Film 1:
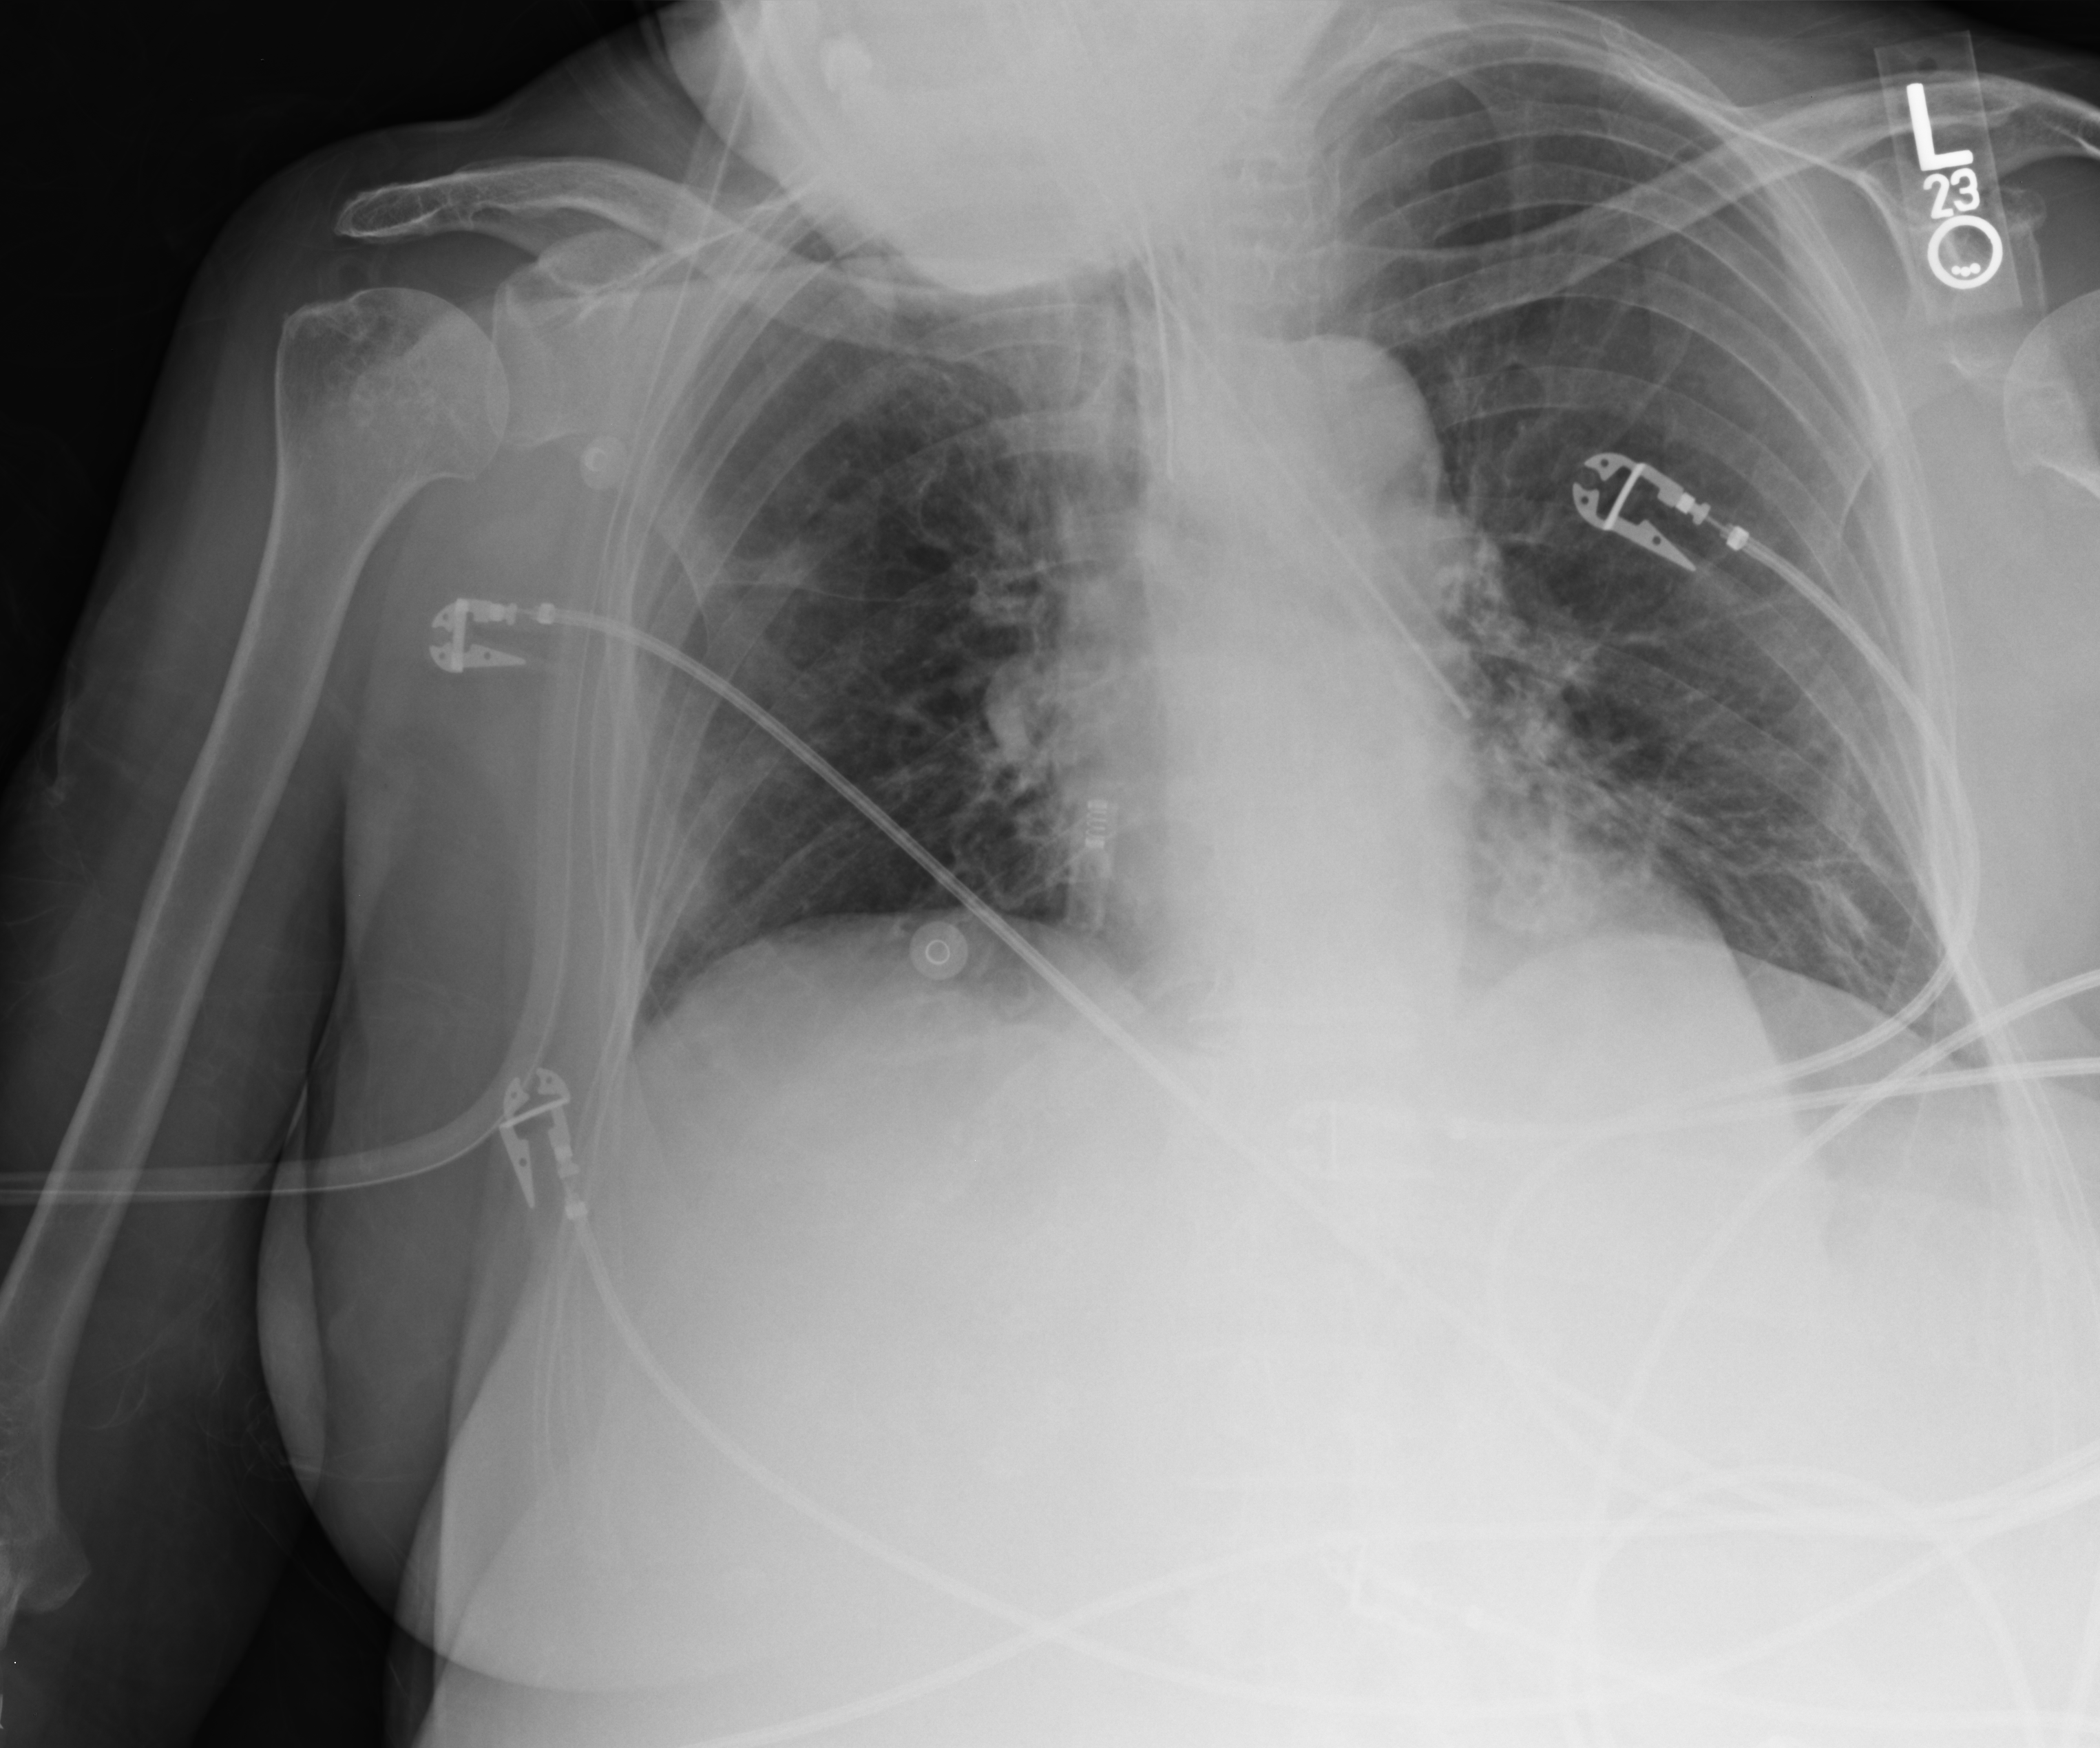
Frontal chest radiograph.
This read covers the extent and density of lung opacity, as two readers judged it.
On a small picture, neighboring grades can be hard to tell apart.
Right lung: clear to one reader; ground-glass opacity involving under 25% to the other. Left lung: one reader saw ground-glass opacity, involving under 25%; the other saw mixed opacity, mostly ground-glass, involving under 25%.
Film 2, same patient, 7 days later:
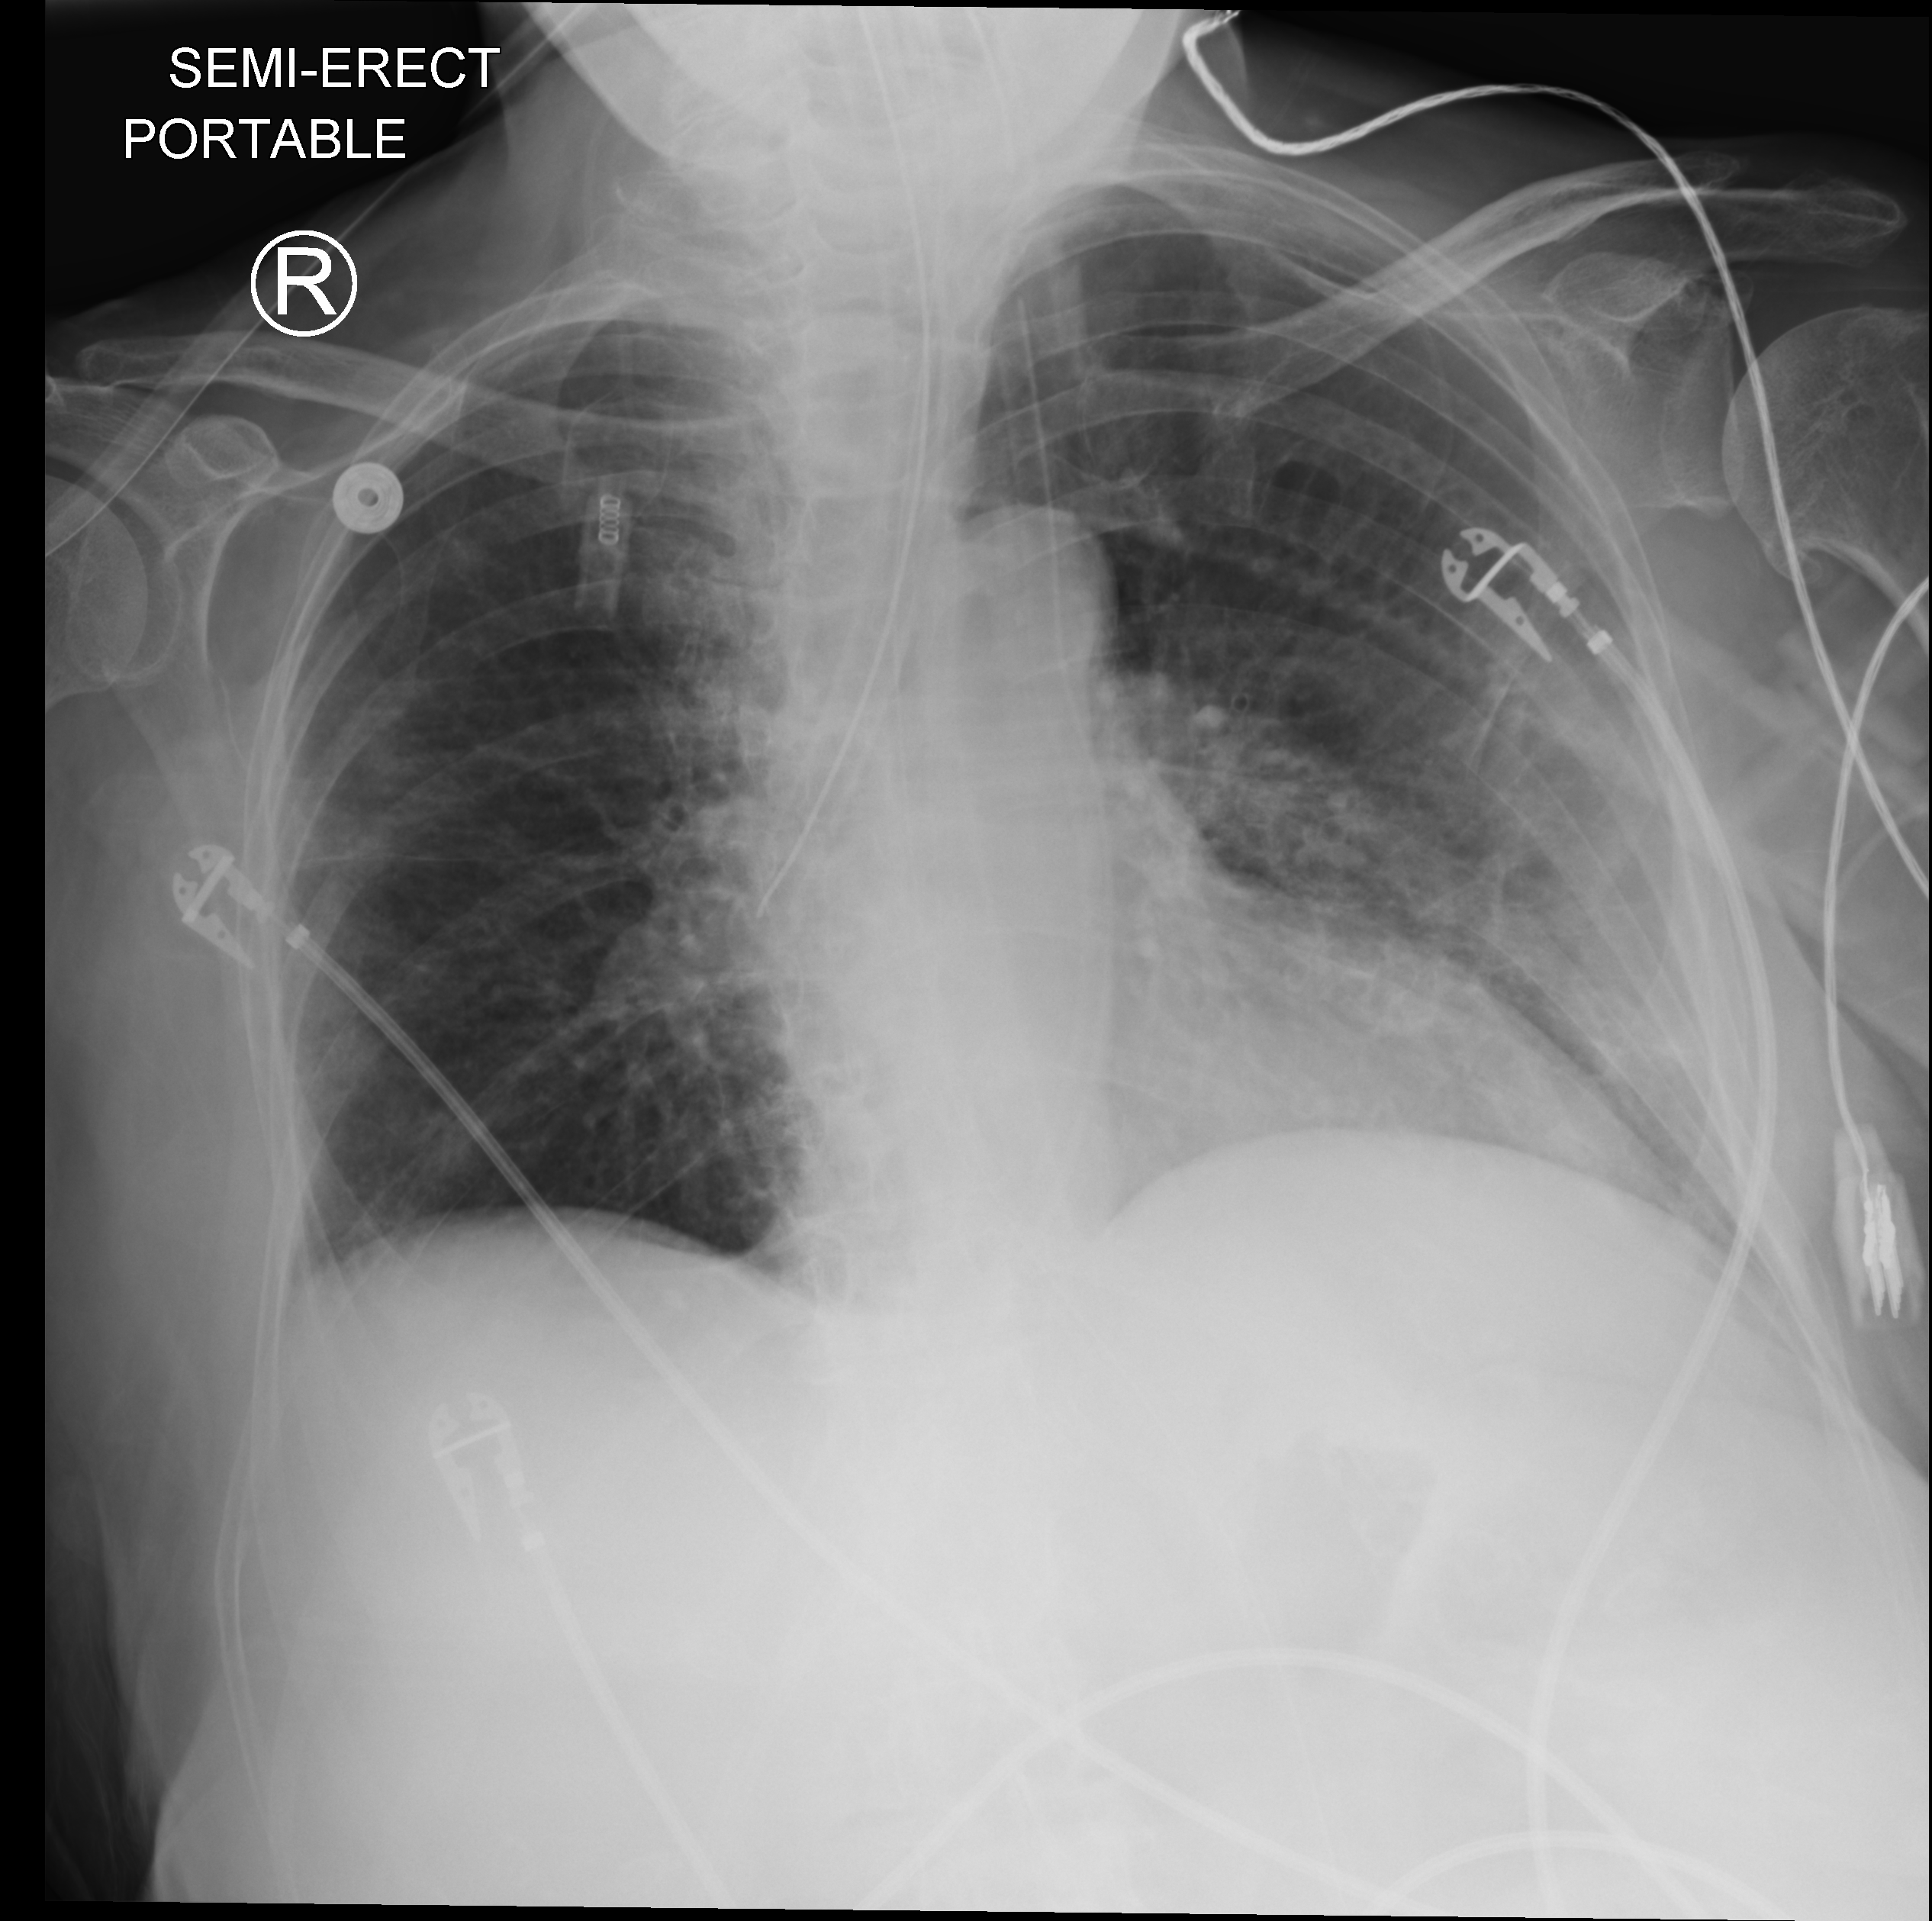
Right lung: clear to one reader; ground-glass opacity involving under 25% to the other. Left lung: one reader saw ground-glass opacity, involving under 25%; the other saw mixed opacity, mostly ground-glass, involving 25–50%.
Mean total extent rose from 1.5 of 8 on the first film to 2 on the last.